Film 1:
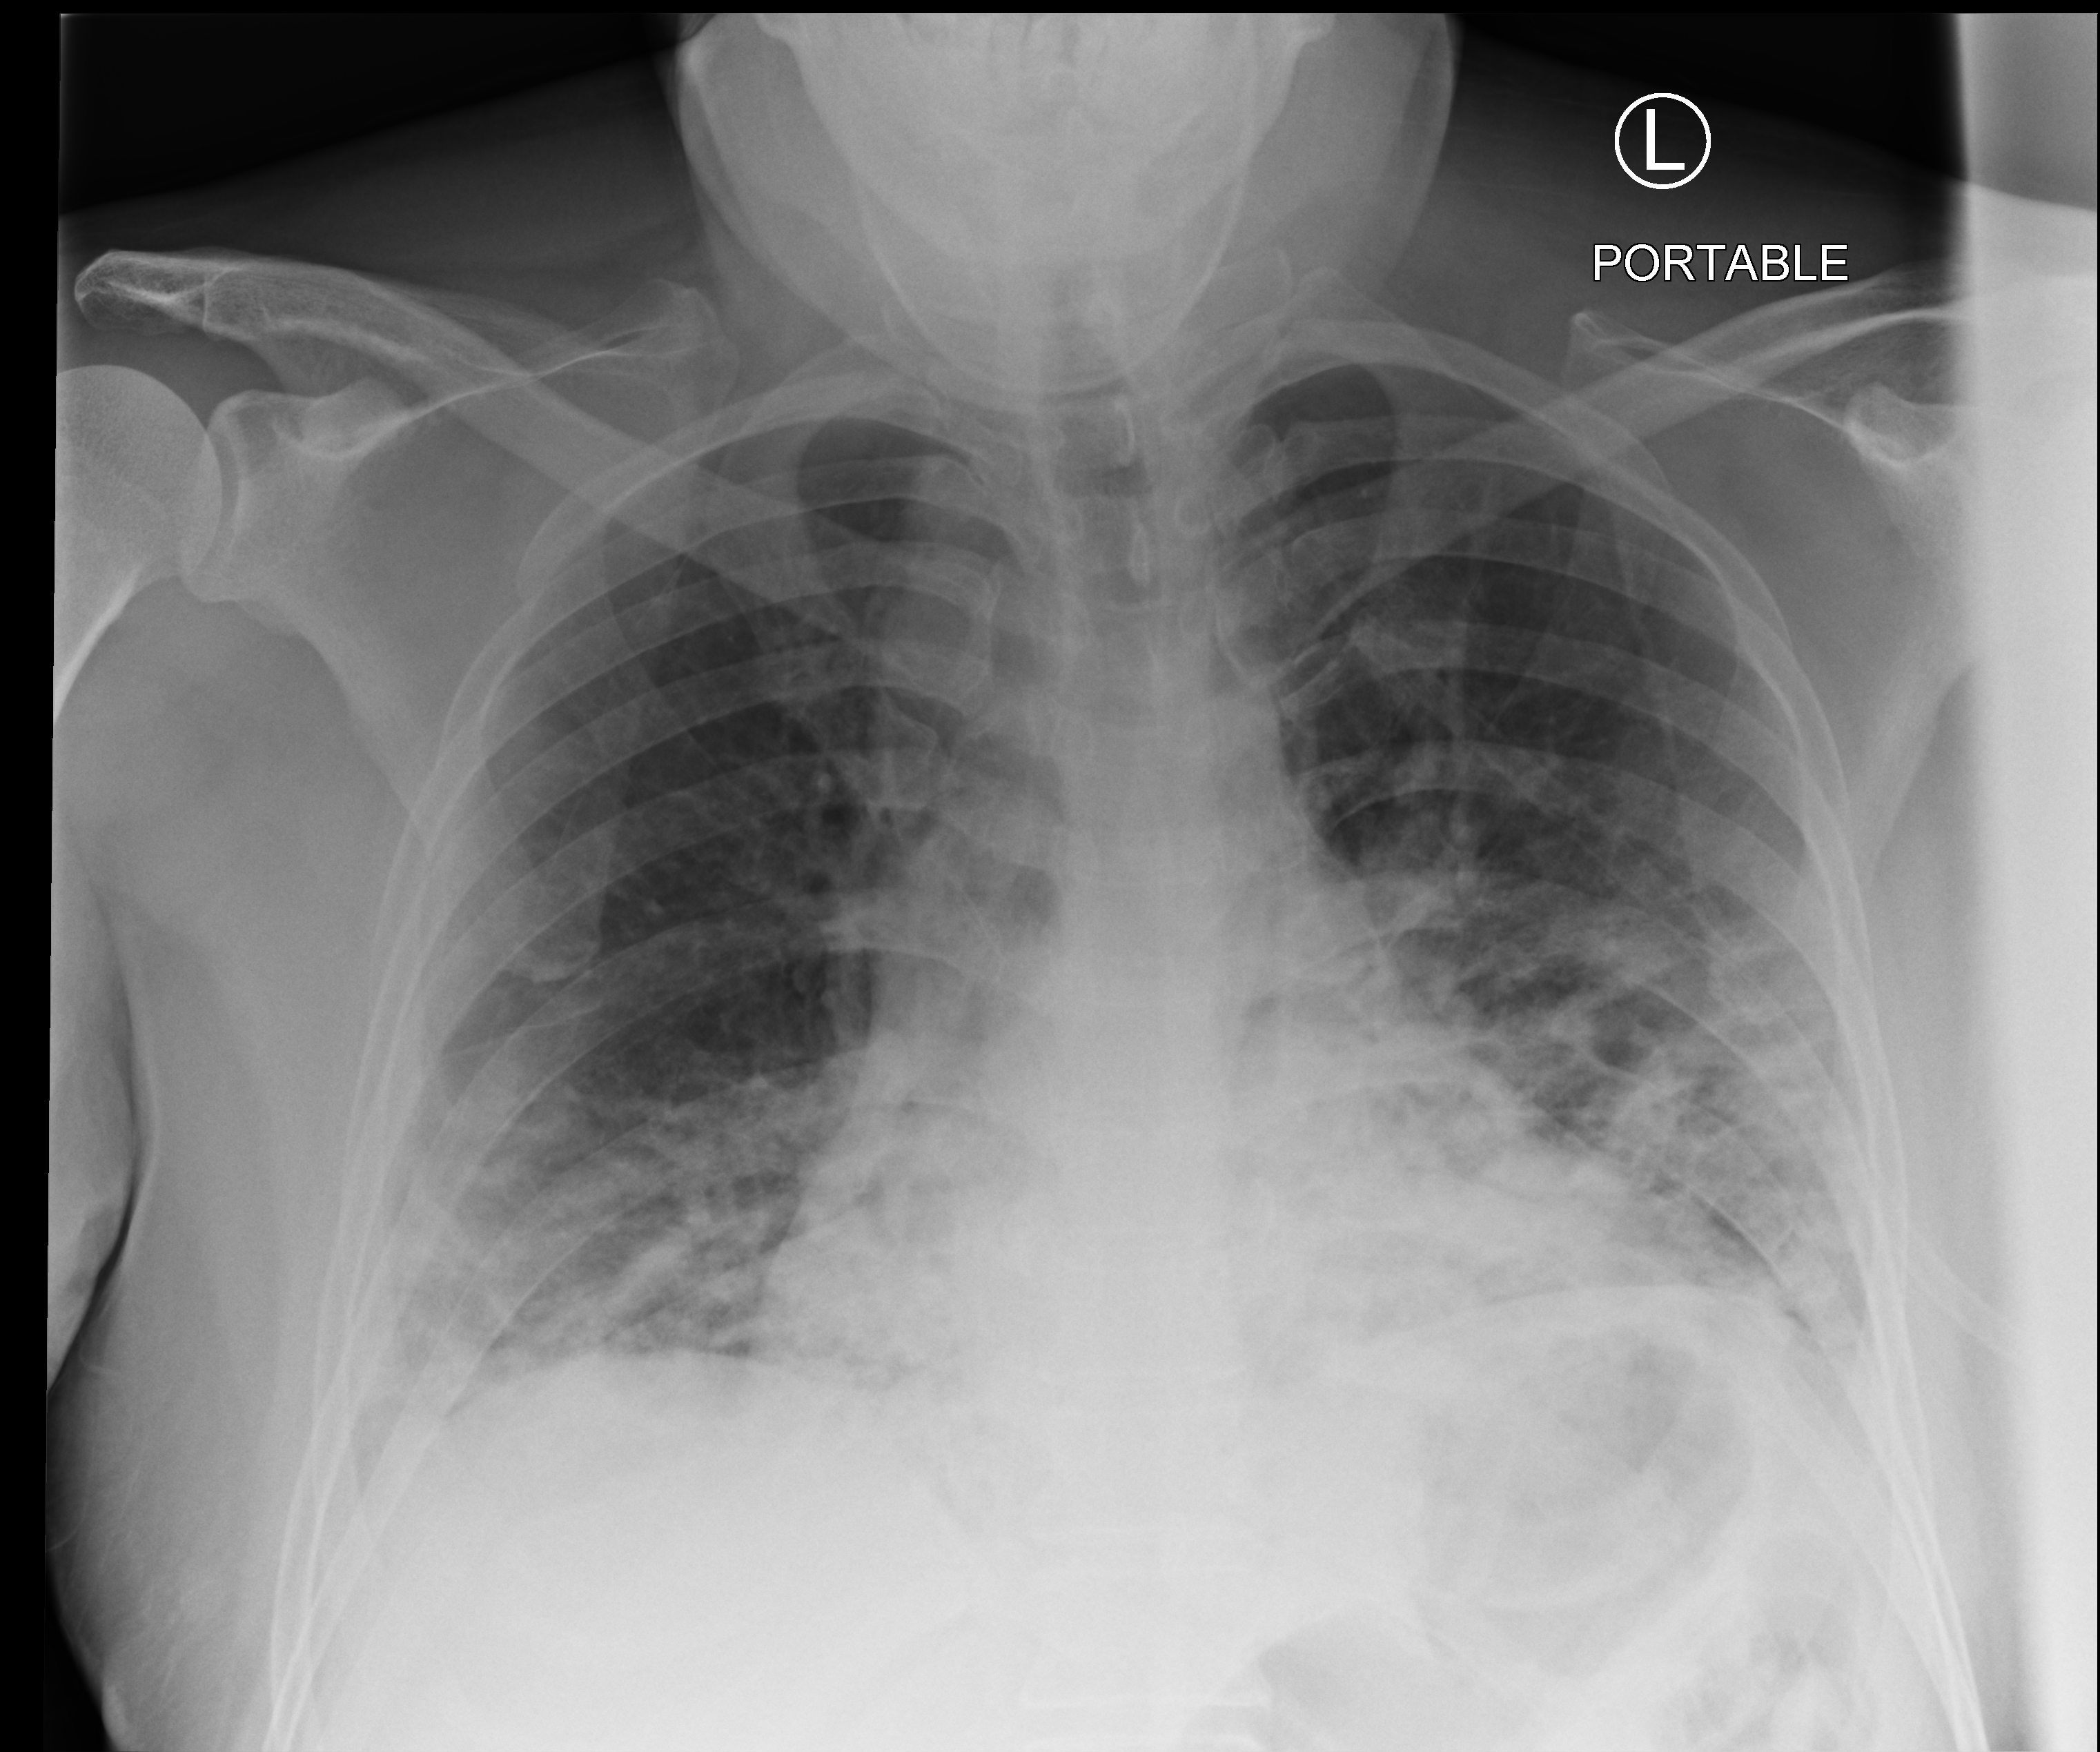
Frontal chest film.
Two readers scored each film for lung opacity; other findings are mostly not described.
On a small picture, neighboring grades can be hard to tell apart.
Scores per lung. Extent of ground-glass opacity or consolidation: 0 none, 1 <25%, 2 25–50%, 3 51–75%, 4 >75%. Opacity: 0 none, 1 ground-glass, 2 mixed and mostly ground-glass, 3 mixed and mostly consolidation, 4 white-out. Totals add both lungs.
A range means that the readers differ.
Right lung extent 1–2, opacity 2; left lung extent 2–3, opacity 2. Mean totals: extent 4 of 8, opacity 4 of 8.
Note: limited view of the left lung.
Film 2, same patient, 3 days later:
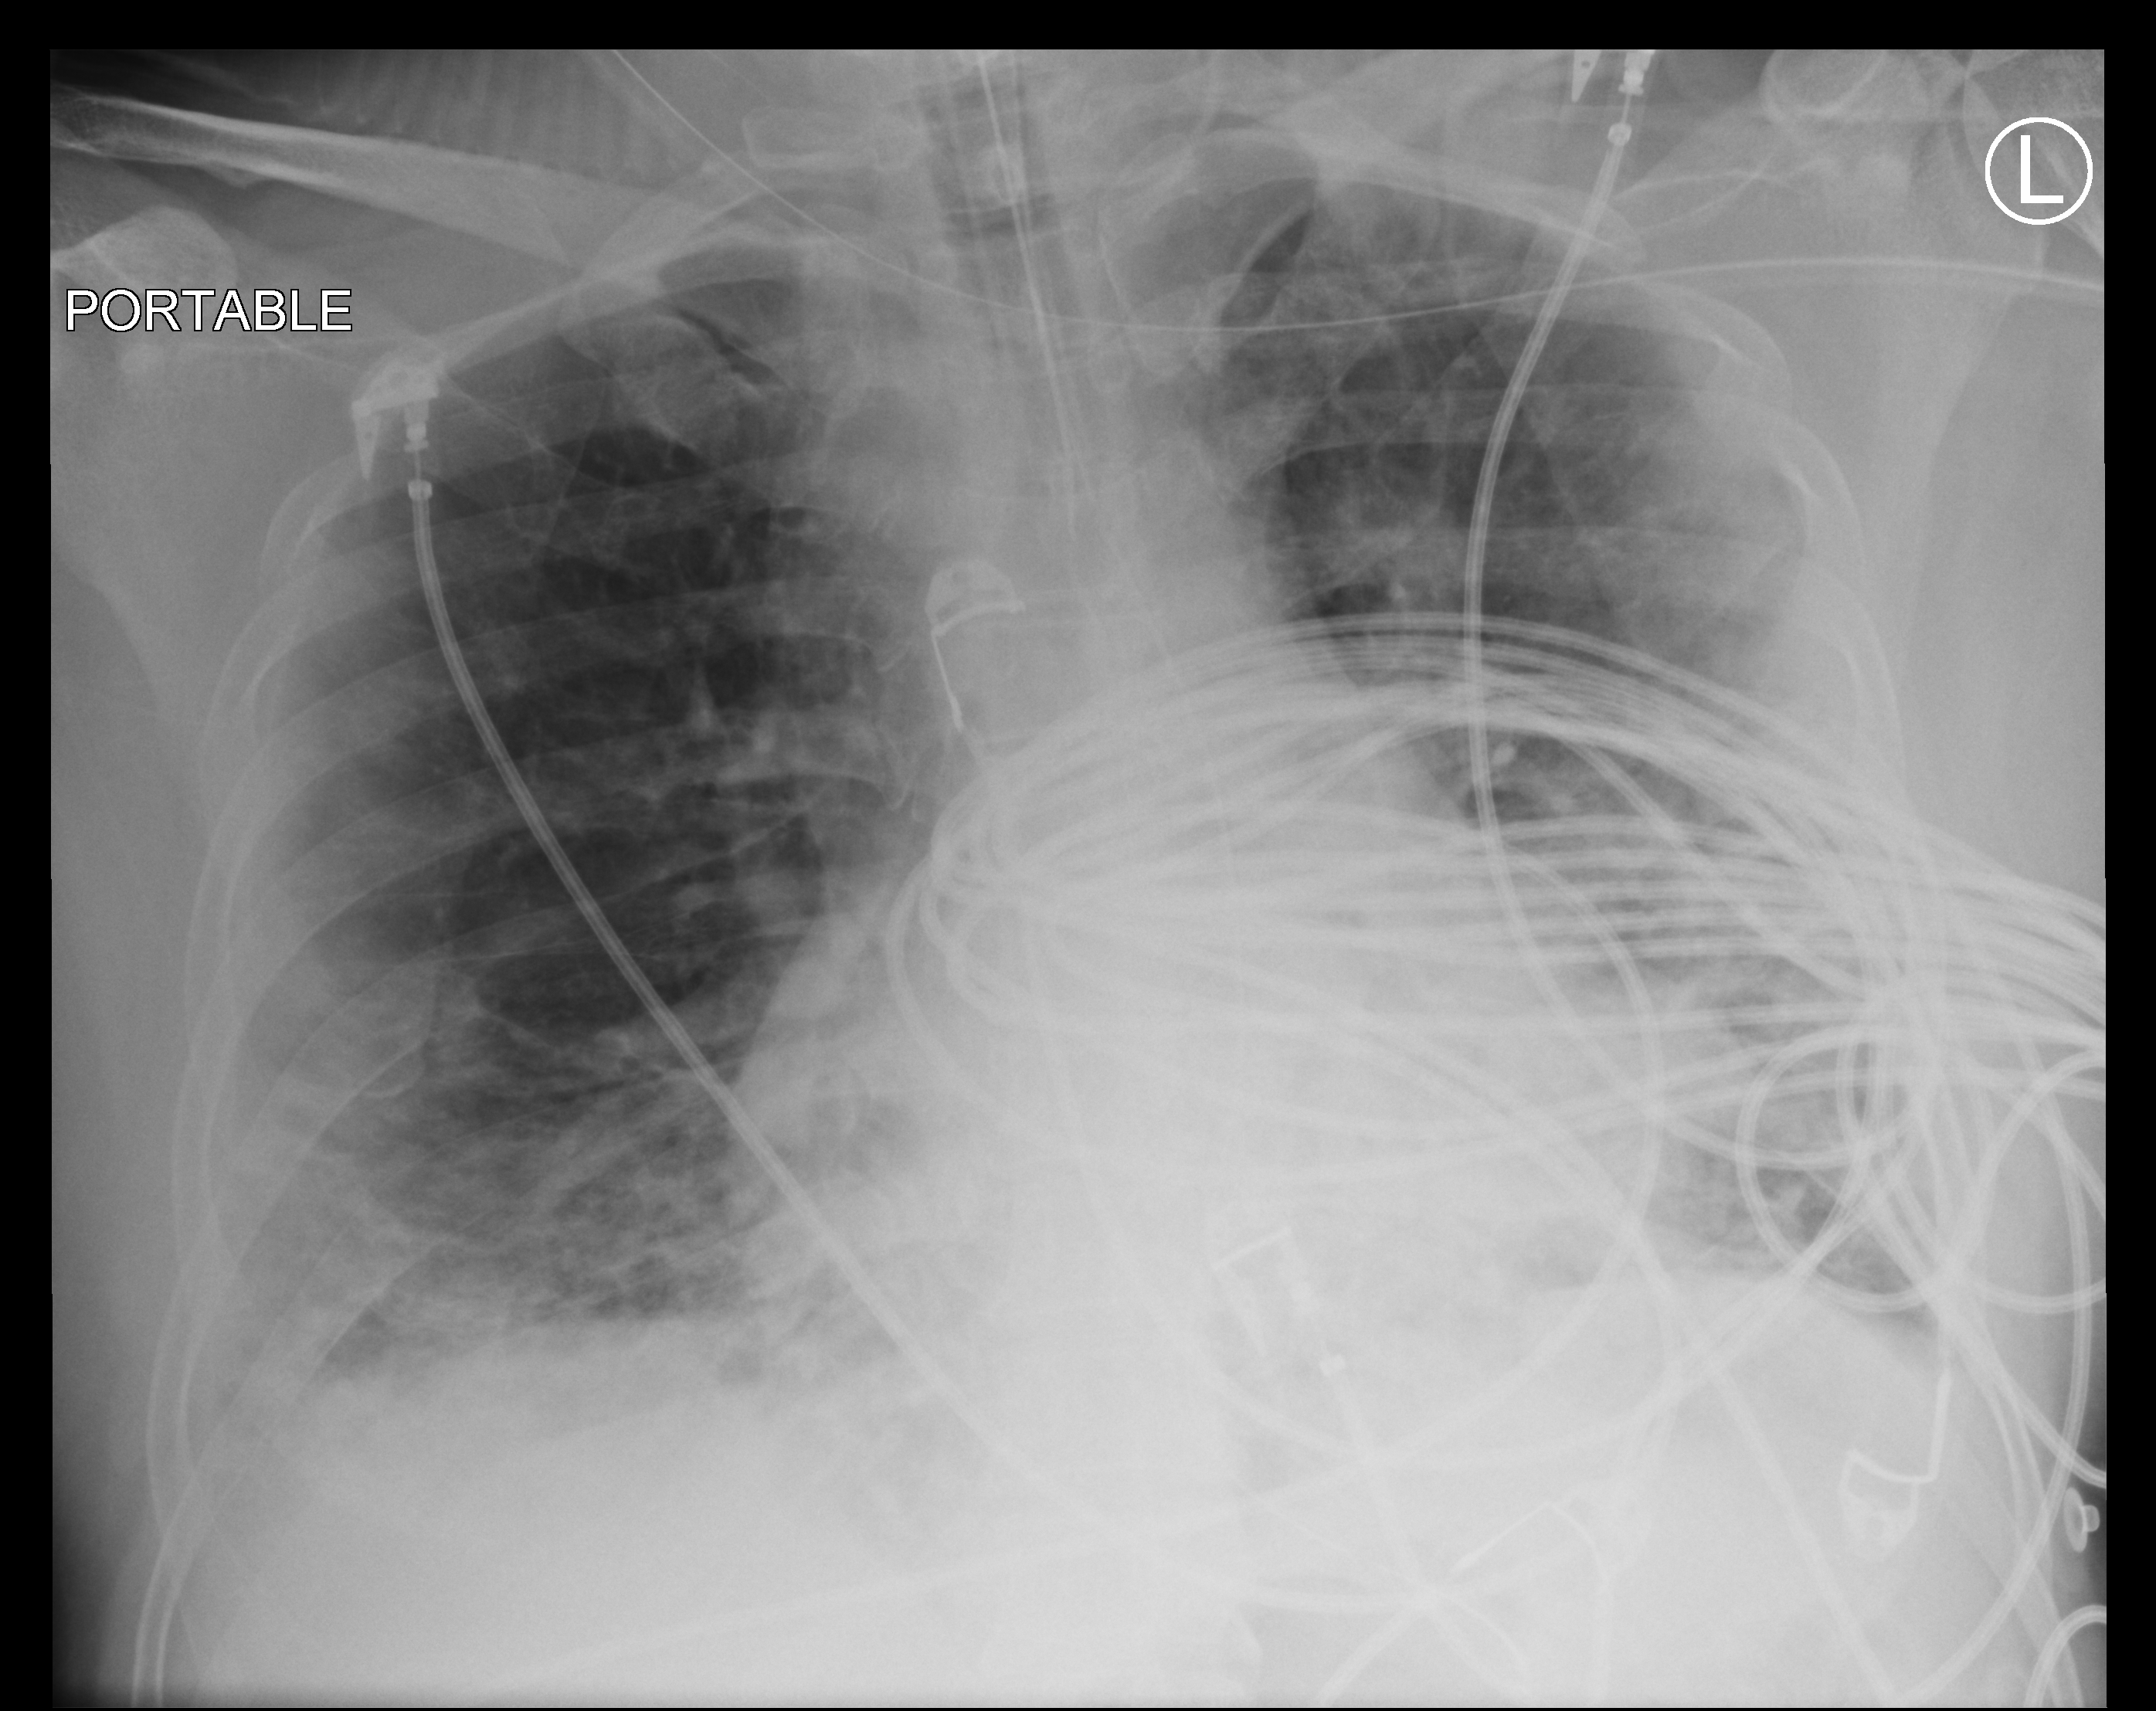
Right lung extent 1–2, opacity 2; left lung extent 2–3, opacity 2. Mean totals: extent 4 of 8, opacity 4 of 8.
Mean total extent is 4 of 8 on both the first and the last film.